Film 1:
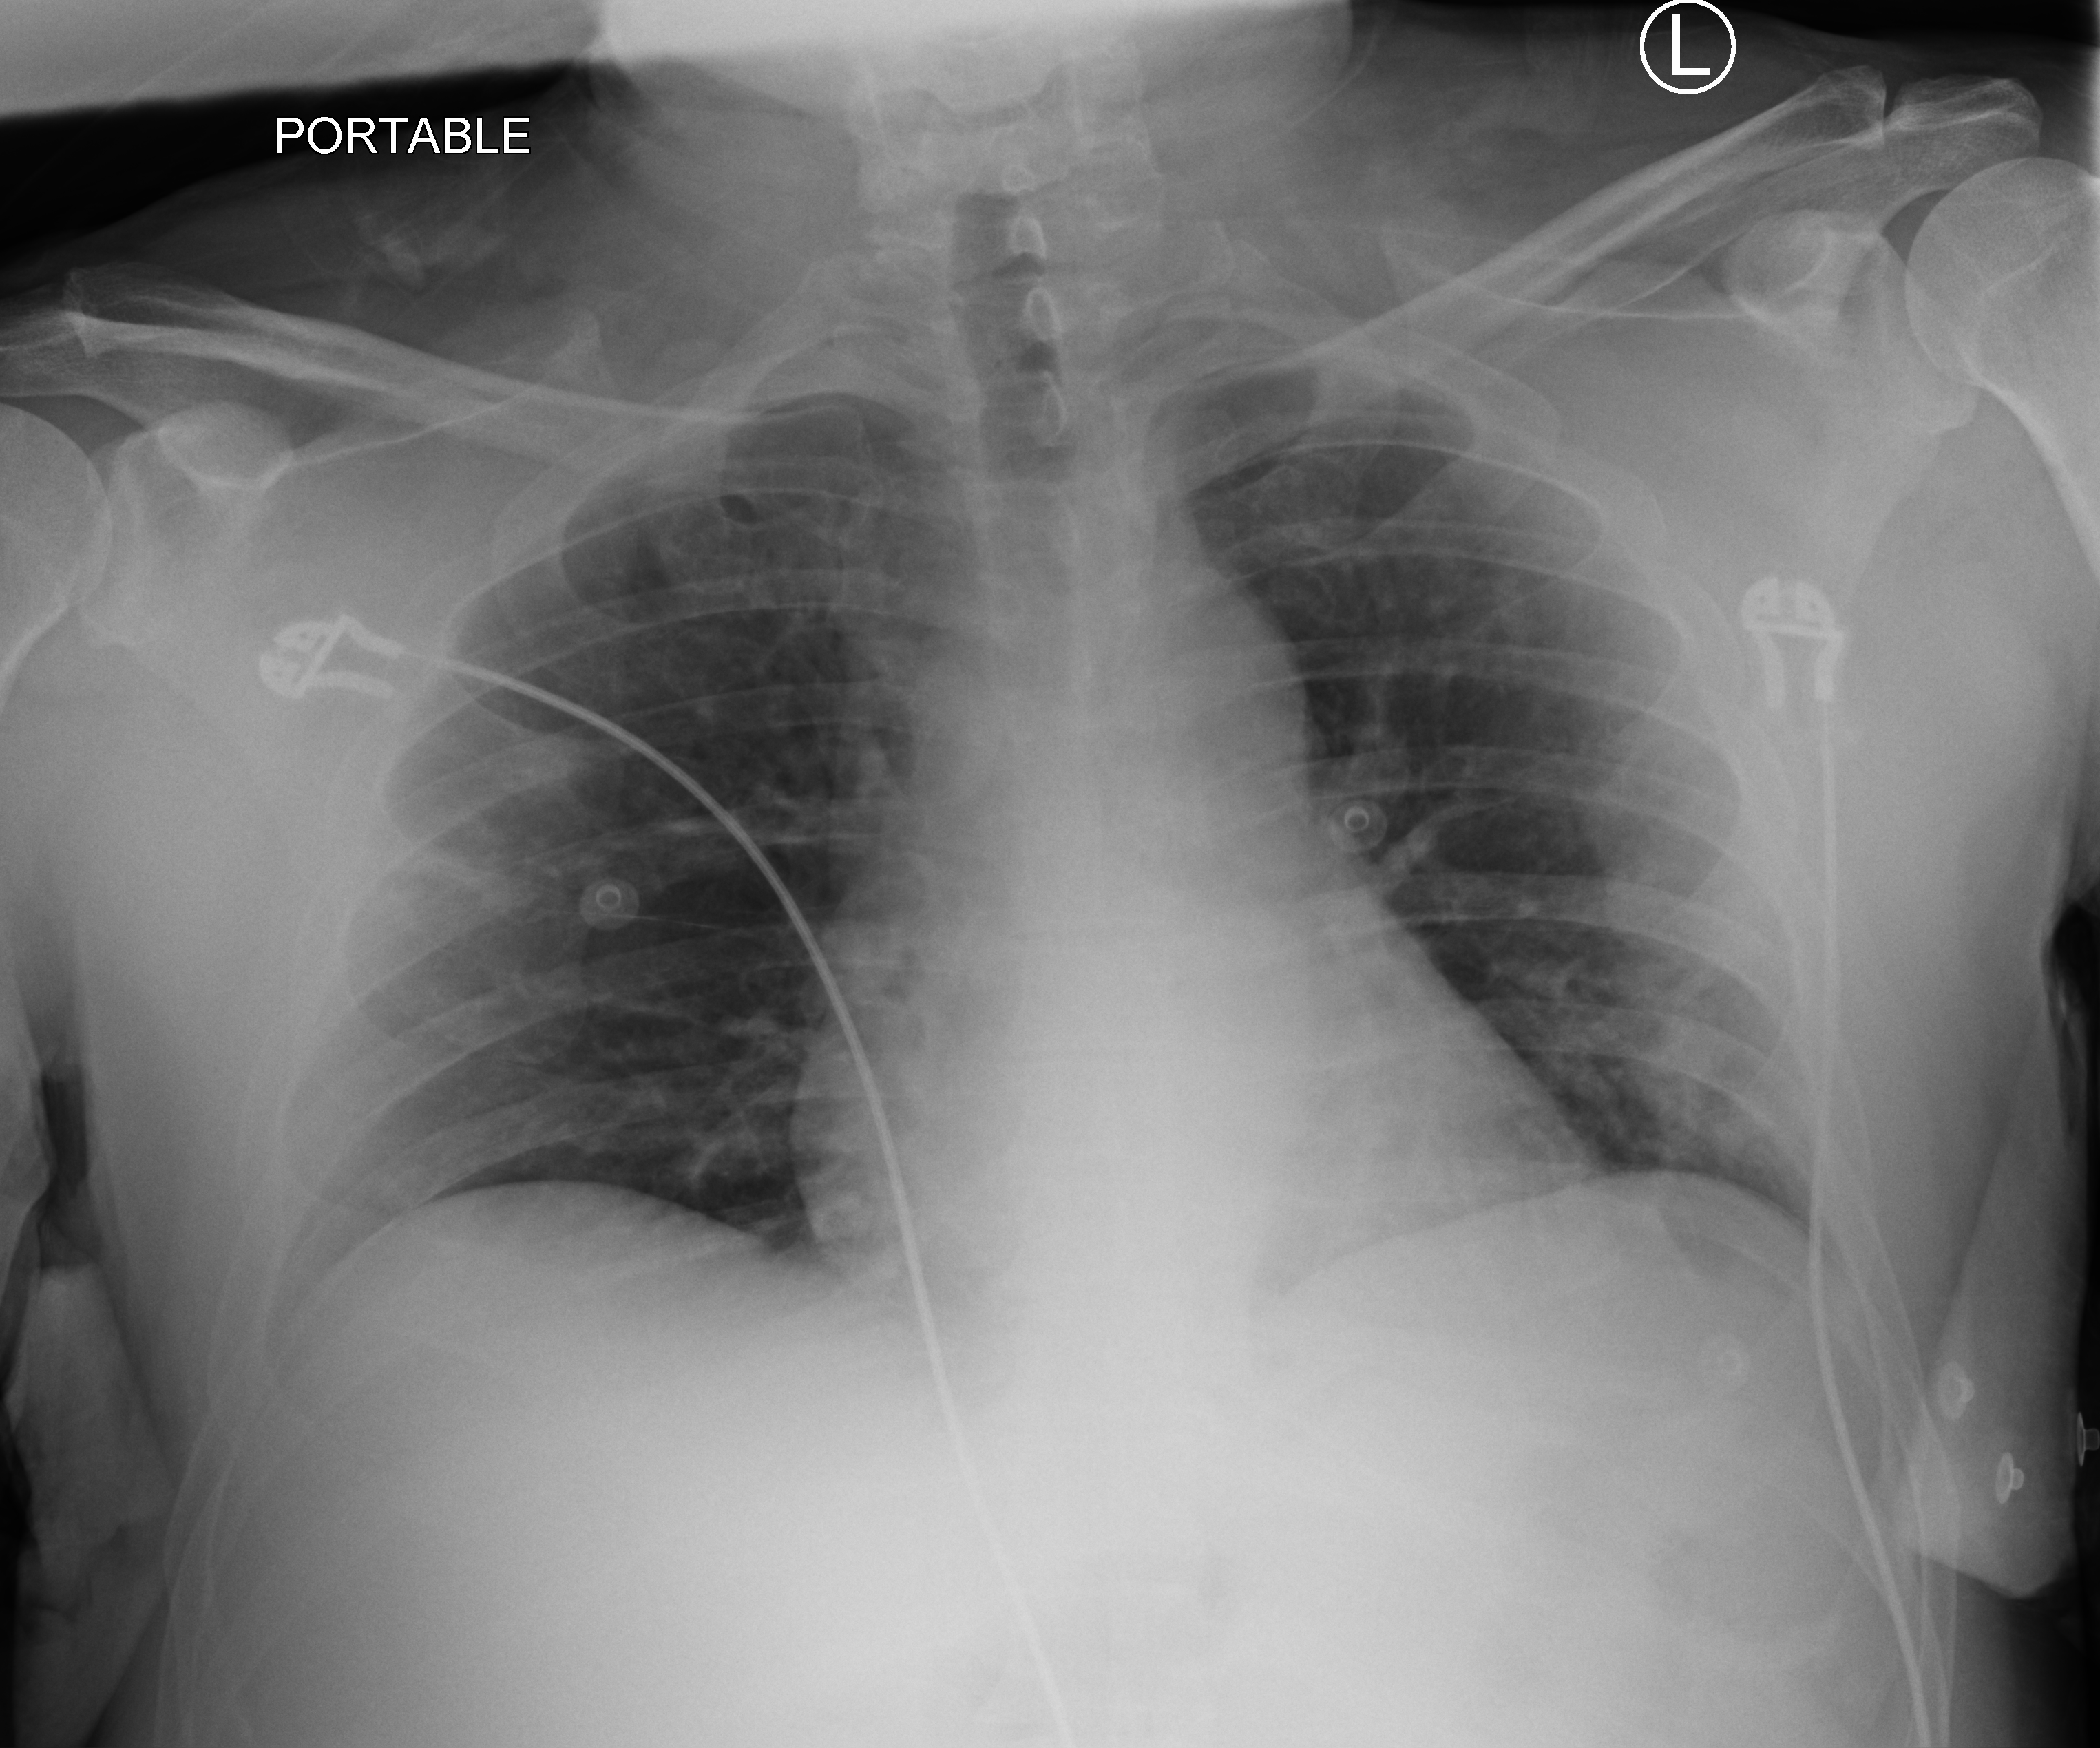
Chest X-ray, frontal view.
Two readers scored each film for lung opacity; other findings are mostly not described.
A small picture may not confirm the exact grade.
Right lung: mixed opacity, mostly ground-glass, involving under 25%. Left lung: one reader saw mixed opacity, mostly ground-glass, involving under 25%; the other saw ground-glass opacity, involving under 25%.
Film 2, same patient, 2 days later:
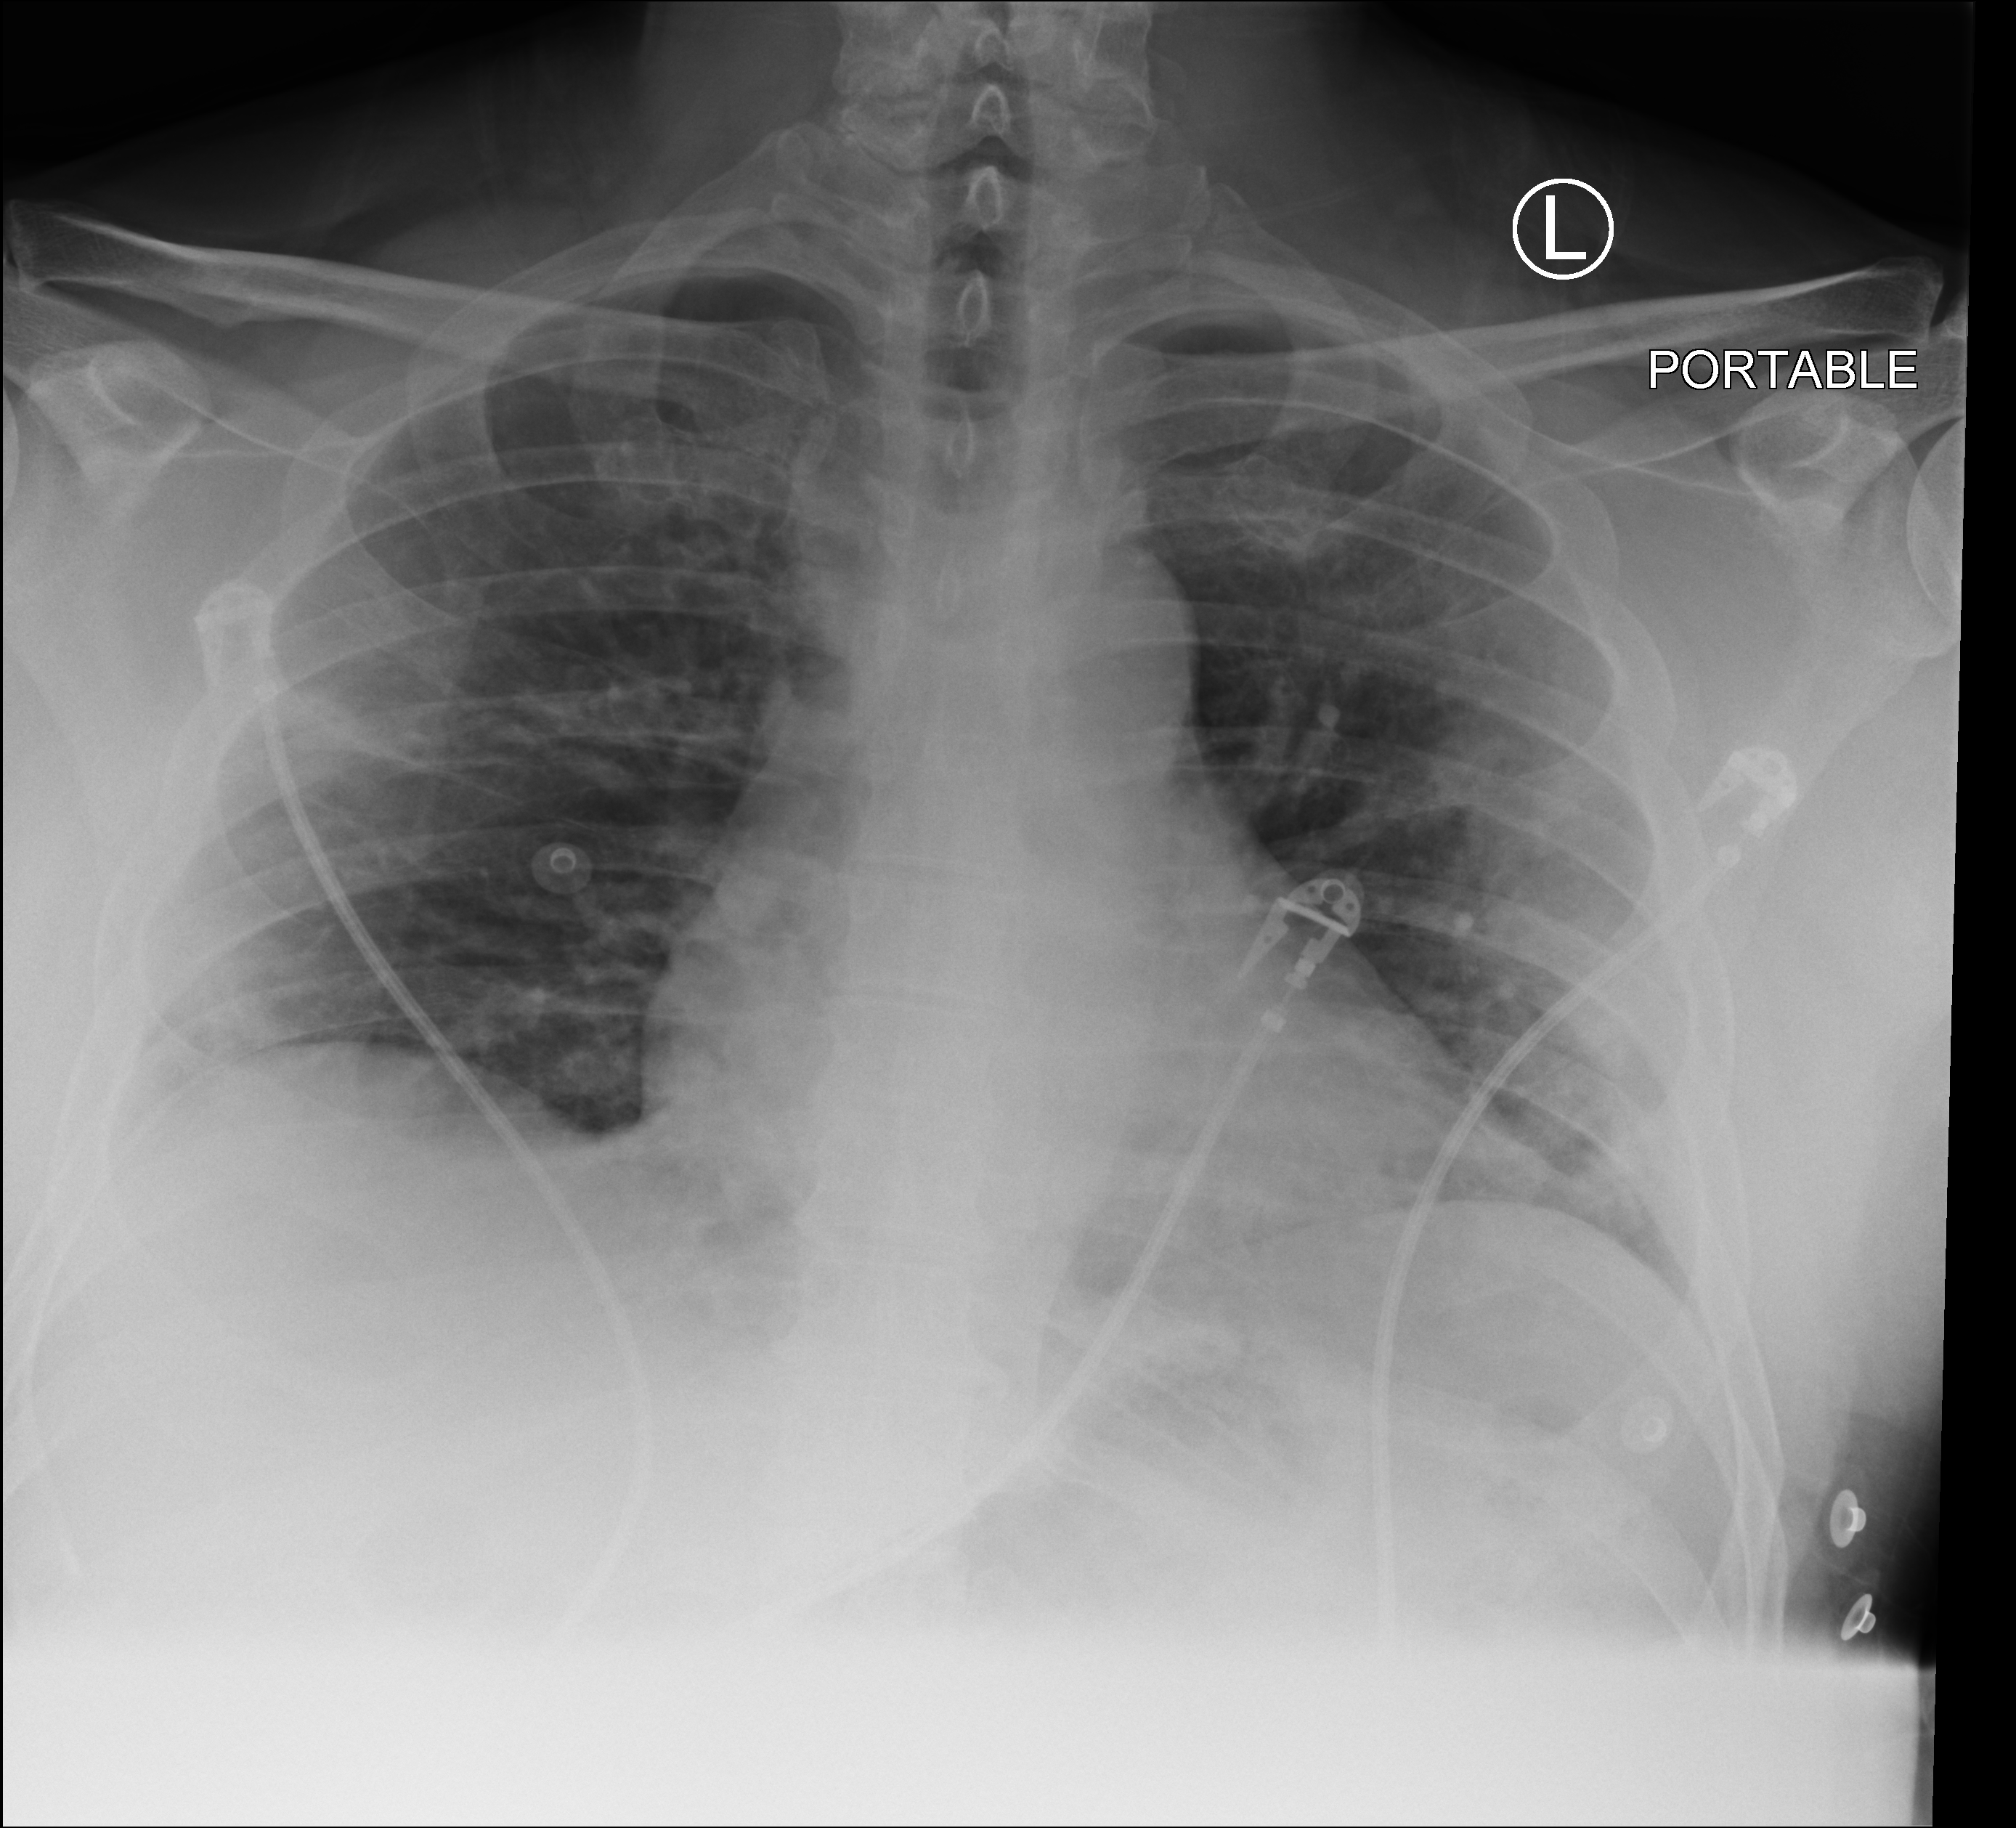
Right lung: one reader saw mixed opacity, mostly ground-glass, involving under 25%; the other saw ground-glass opacity, involving under 25%. Left lung: mixed opacity, mostly ground-glass, involving up to 50% (readers differ).
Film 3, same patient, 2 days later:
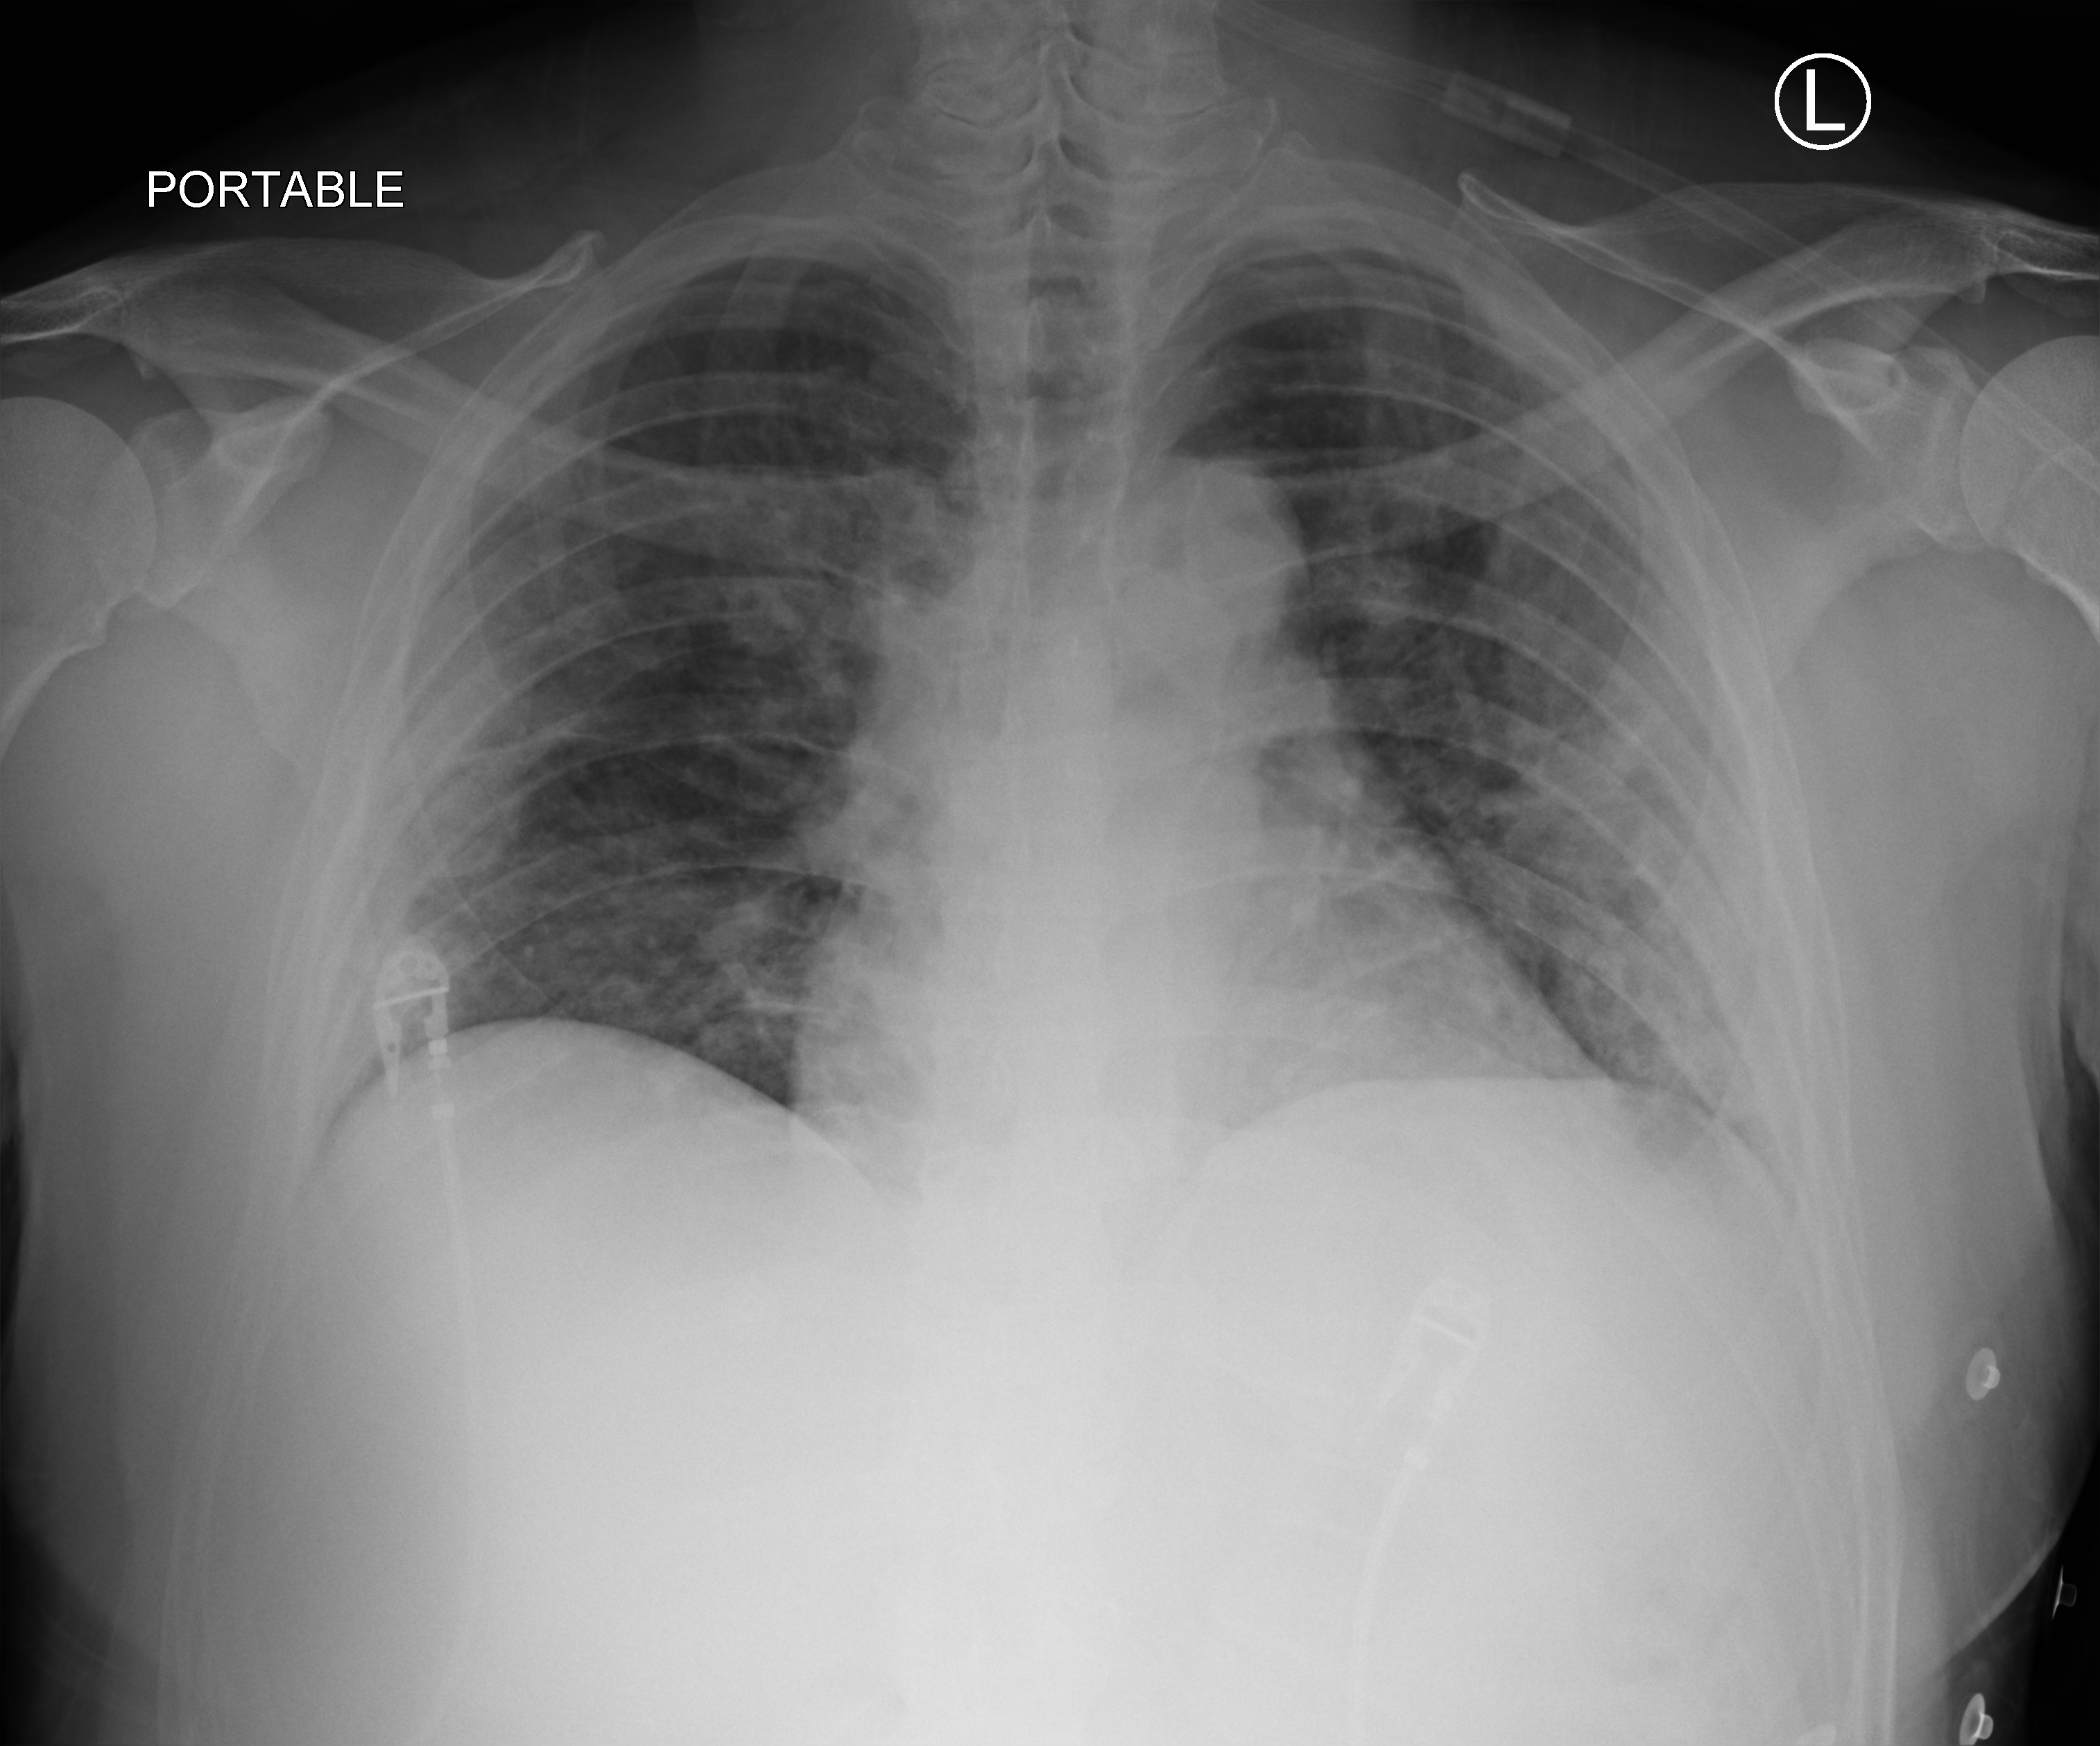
Right lung: ground-glass opacity, involving under 25%. Left lung: mixed opacity, mostly ground-glass, involving up to 50% (readers differ).
Mean total extent rose from 2 of 8 on the first film to 2.5 on the last.